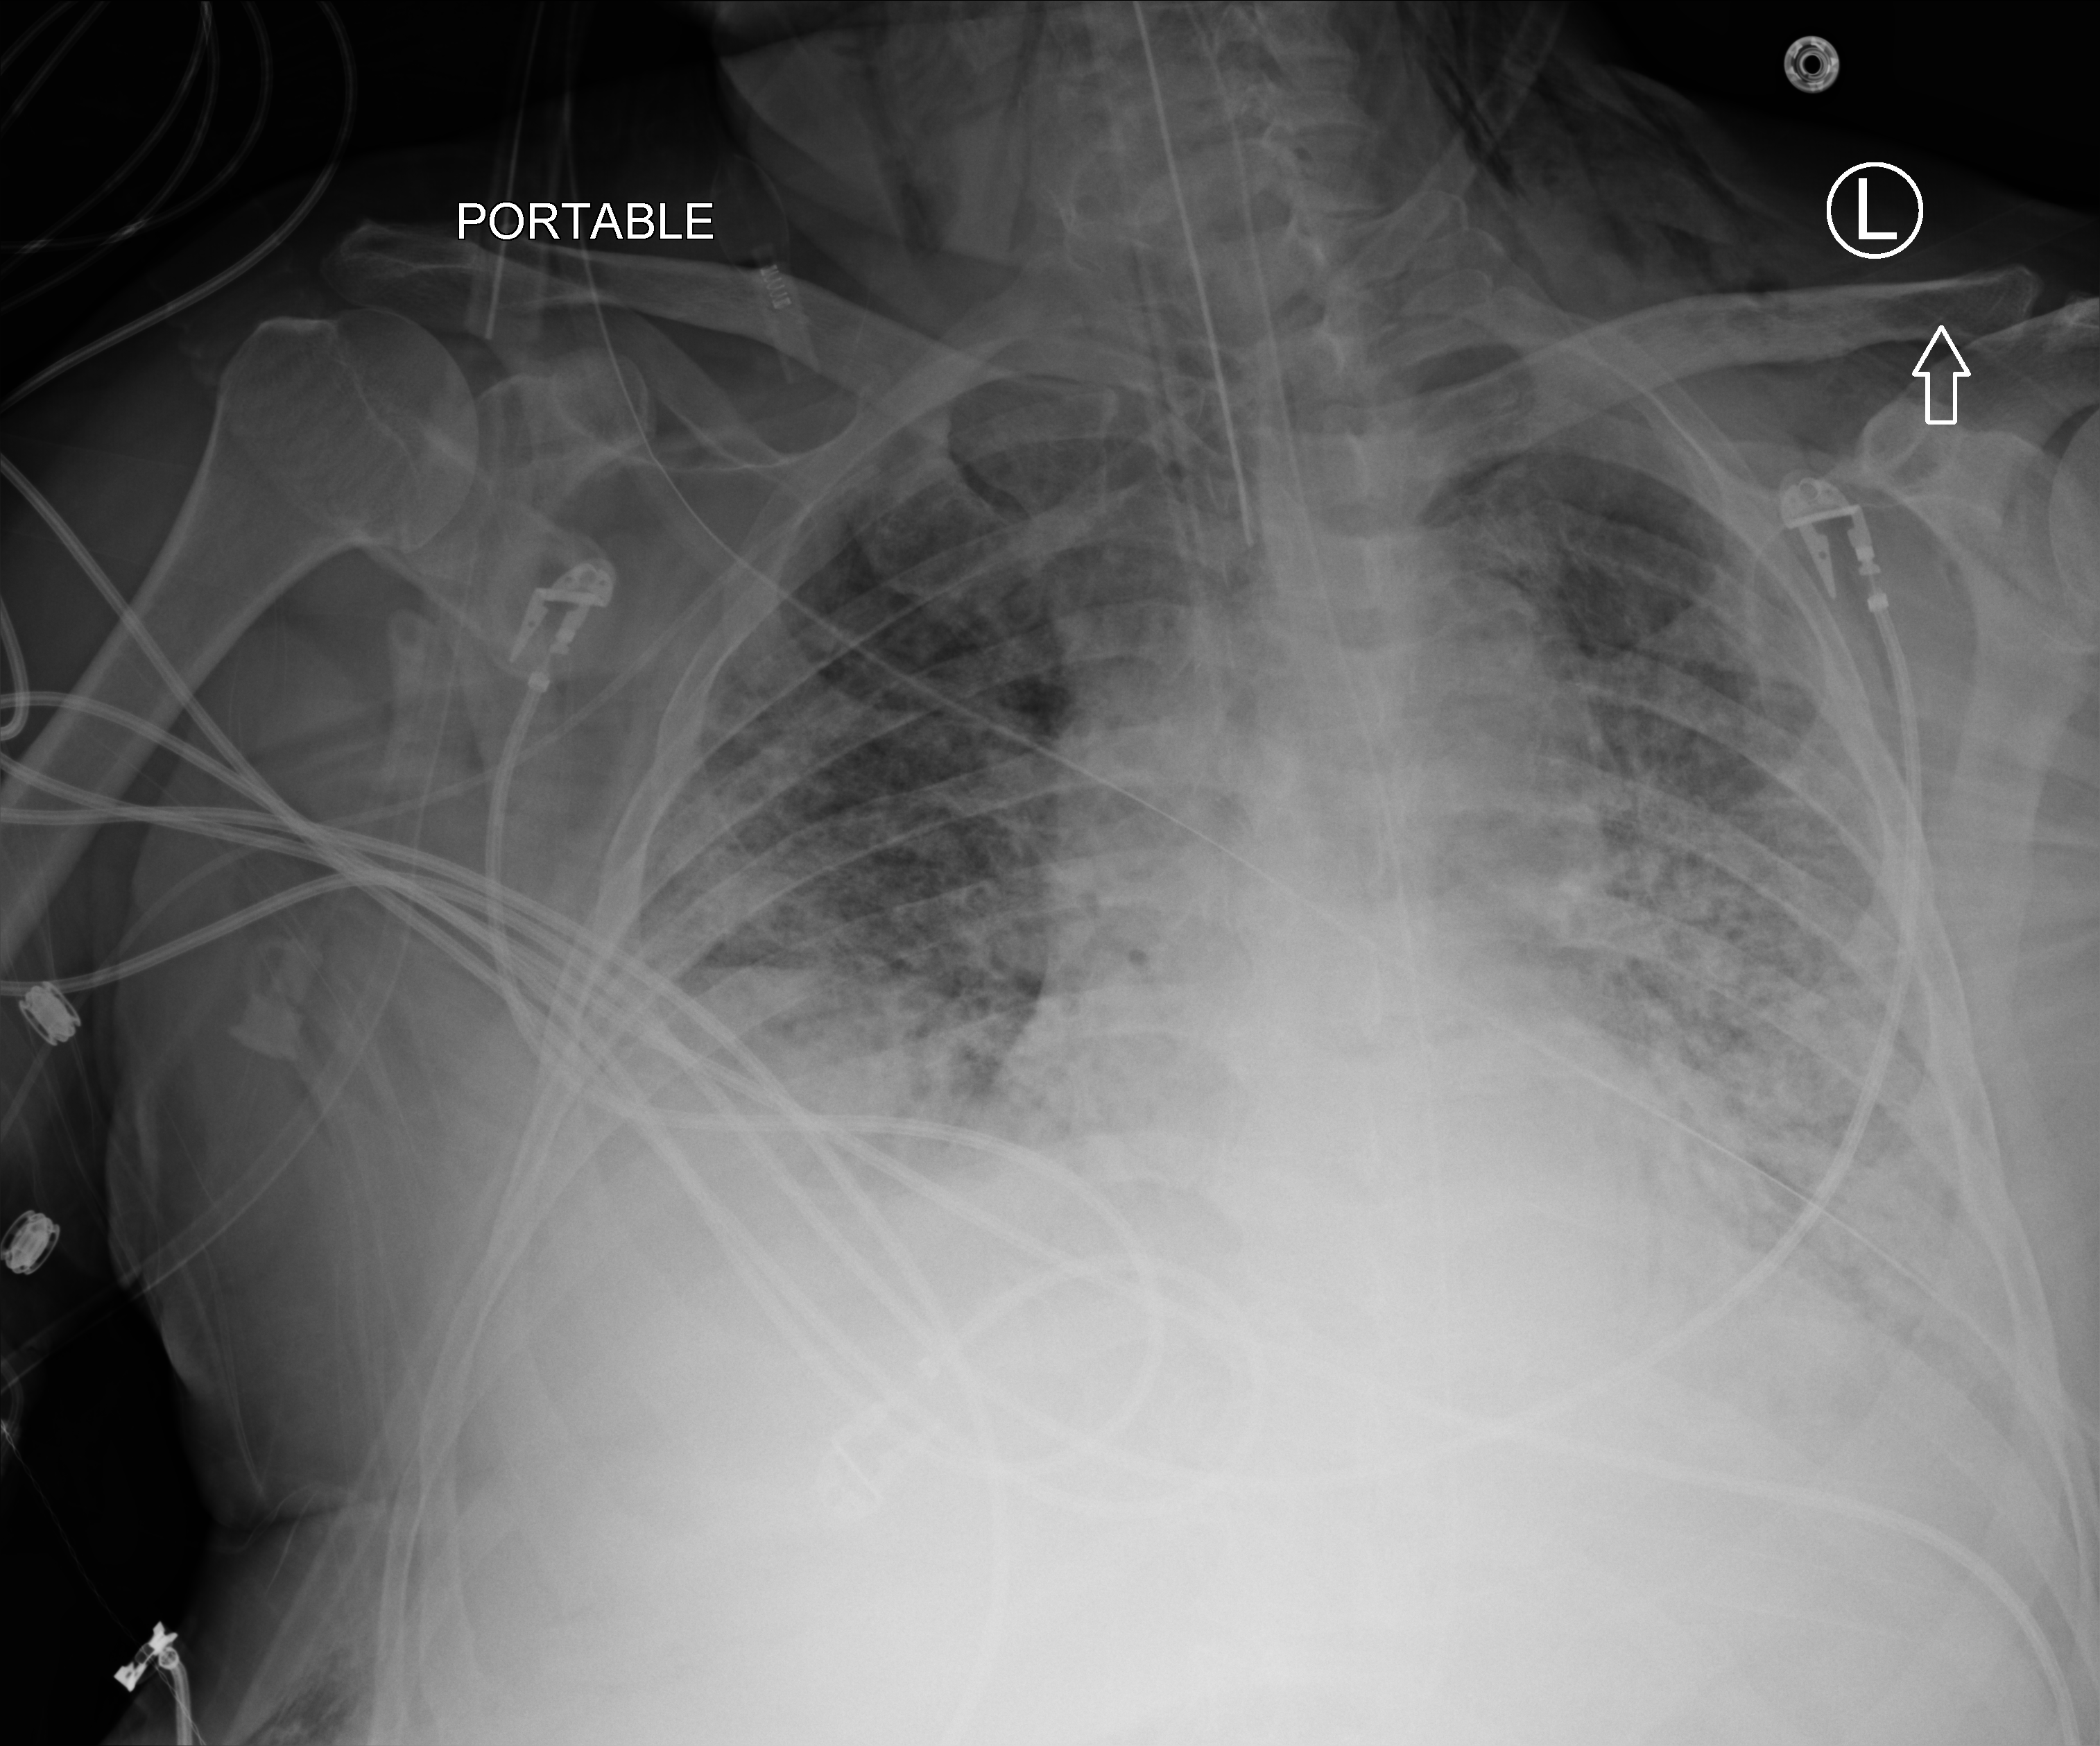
Chest X-ray, frontal view.
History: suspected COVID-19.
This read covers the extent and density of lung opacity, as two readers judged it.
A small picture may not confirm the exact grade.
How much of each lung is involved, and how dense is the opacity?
Right lung: one reader saw mixed opacity, mostly ground-glass, involving 51–75%; the other saw mixed opacity, mostly consolidation, involving 51–75%. Left lung: mixed opacity, mostly consolidation, involving 51–75%.